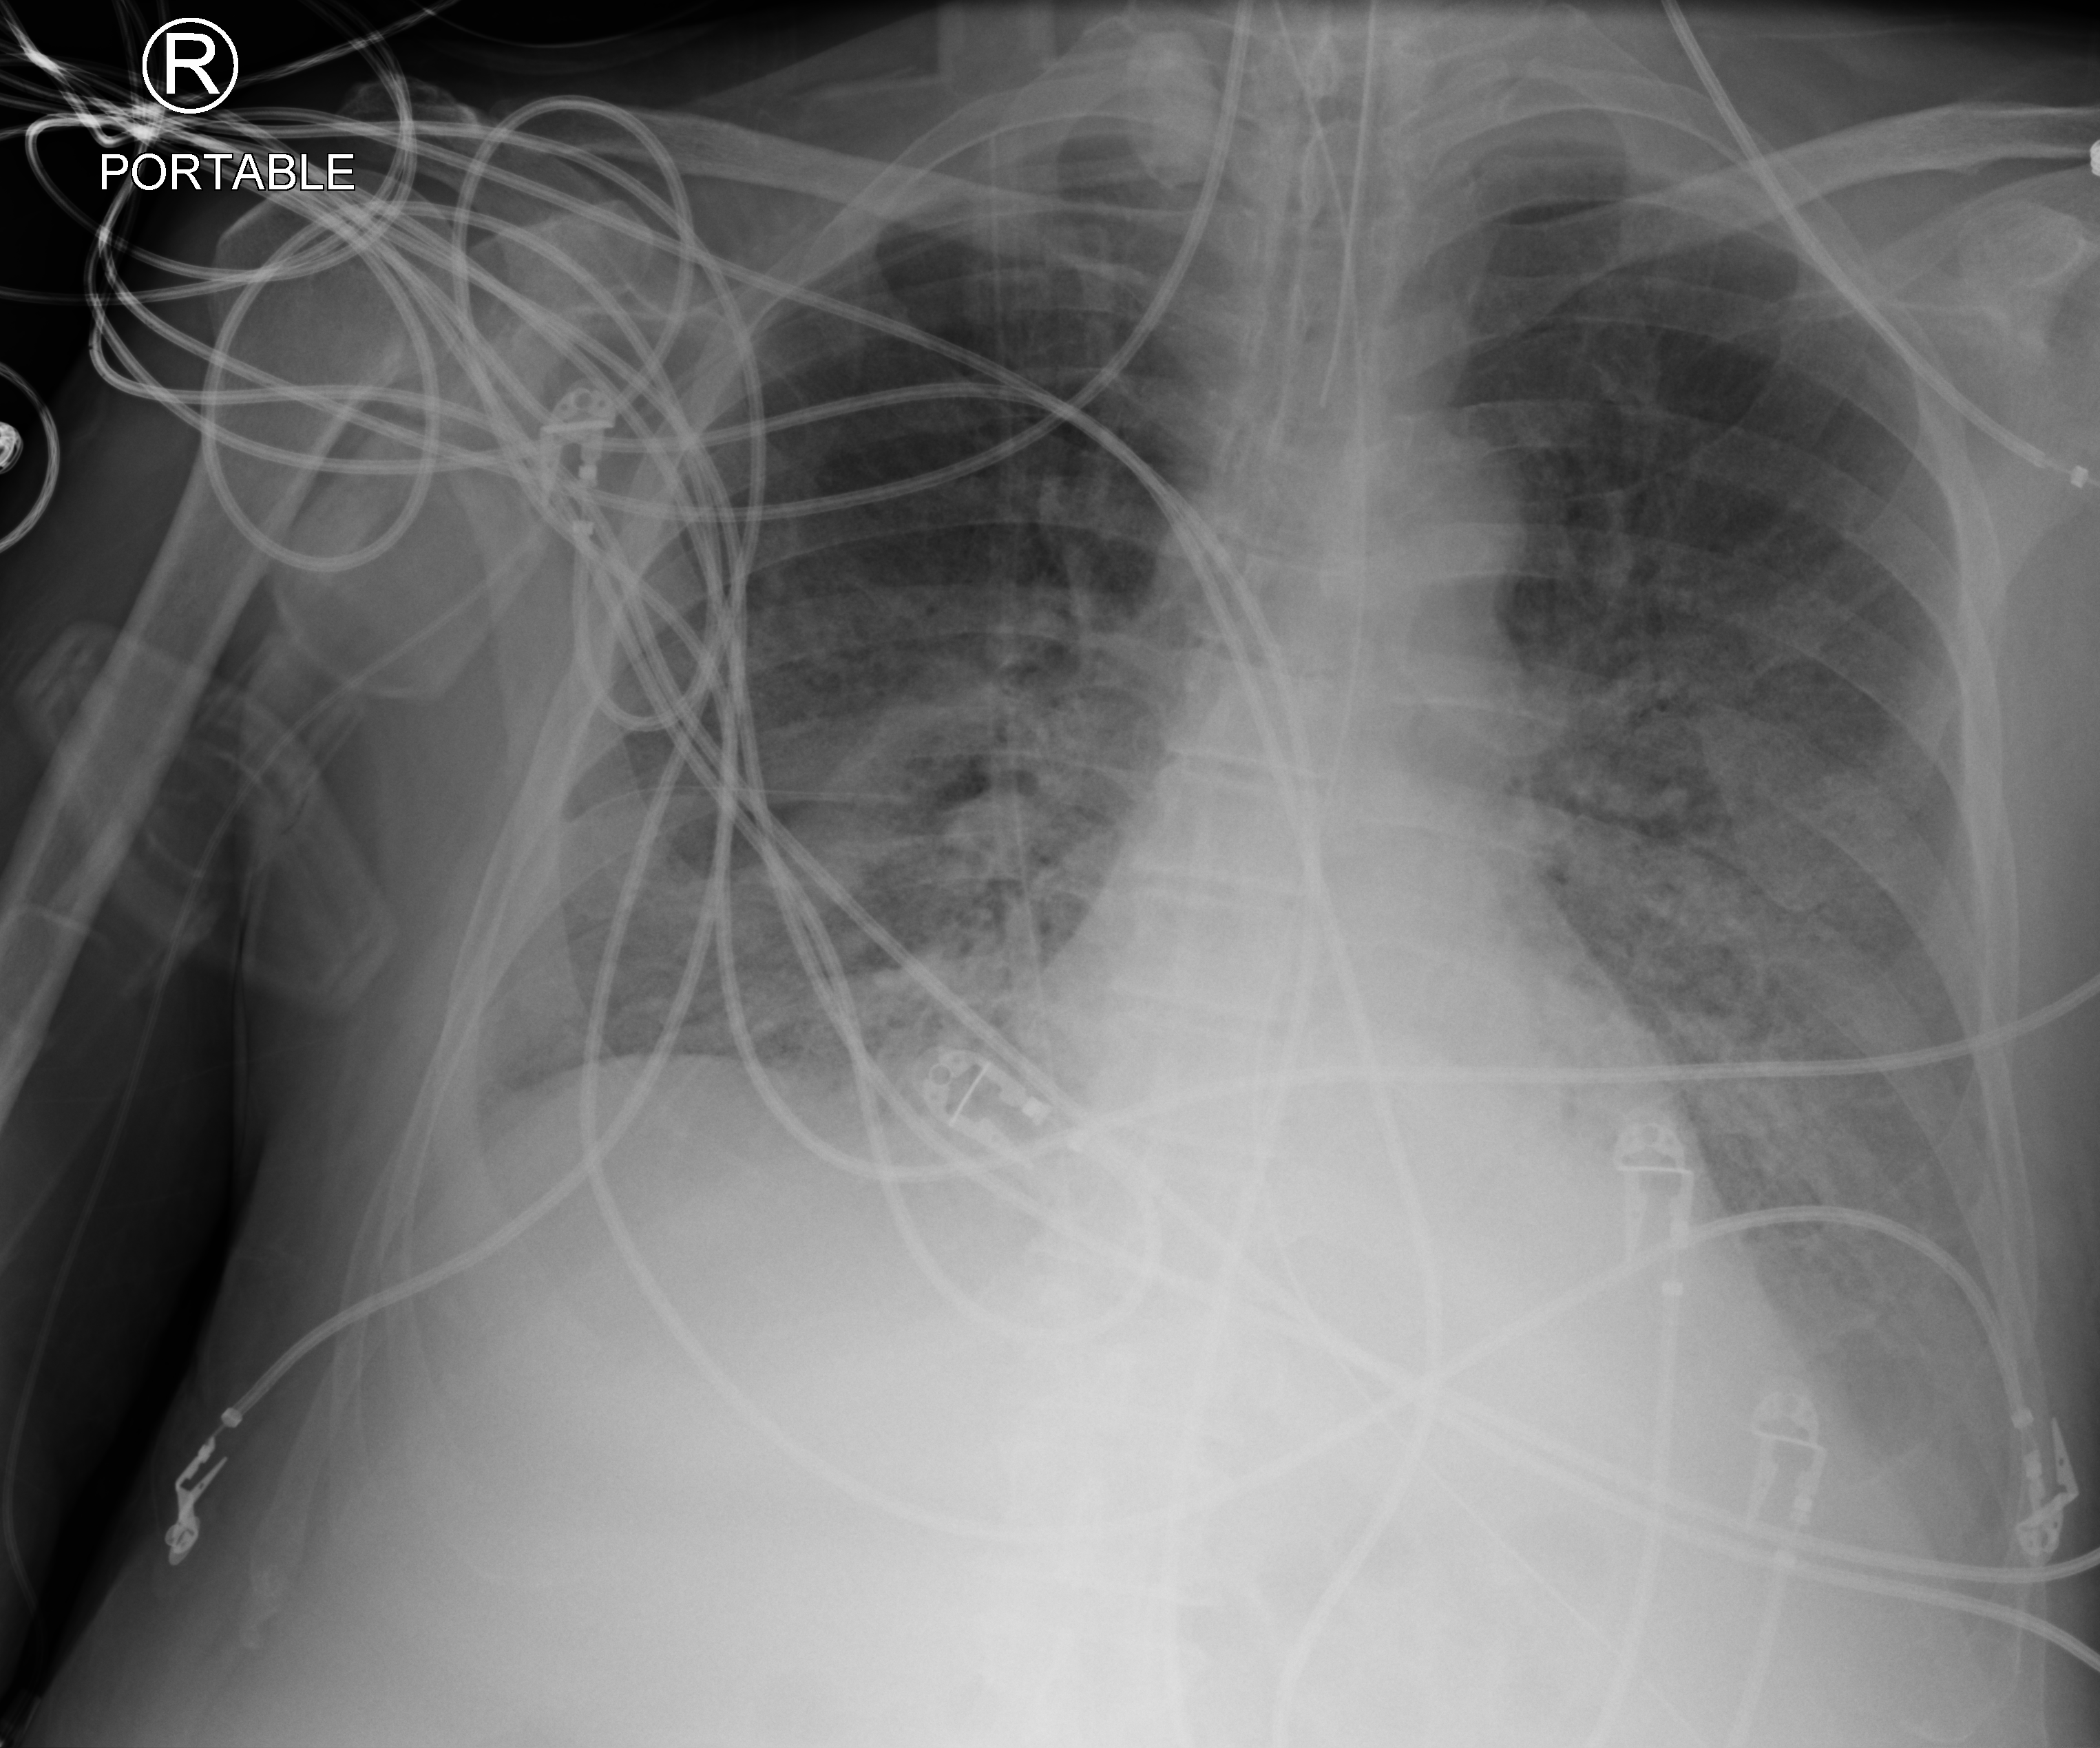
Frontal chest radiograph.
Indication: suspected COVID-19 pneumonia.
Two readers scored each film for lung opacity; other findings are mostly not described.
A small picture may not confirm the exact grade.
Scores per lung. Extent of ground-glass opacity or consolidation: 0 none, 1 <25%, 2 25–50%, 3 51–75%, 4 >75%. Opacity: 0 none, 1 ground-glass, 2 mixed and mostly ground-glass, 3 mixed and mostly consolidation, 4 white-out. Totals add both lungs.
{"reads": [{"right_extent": 2, "right_opacity": 3, "left_extent": 3, "left_opacity": 3}, {"right_extent": 3, "right_opacity": 2, "left_extent": 3, "left_opacity": 2}]}